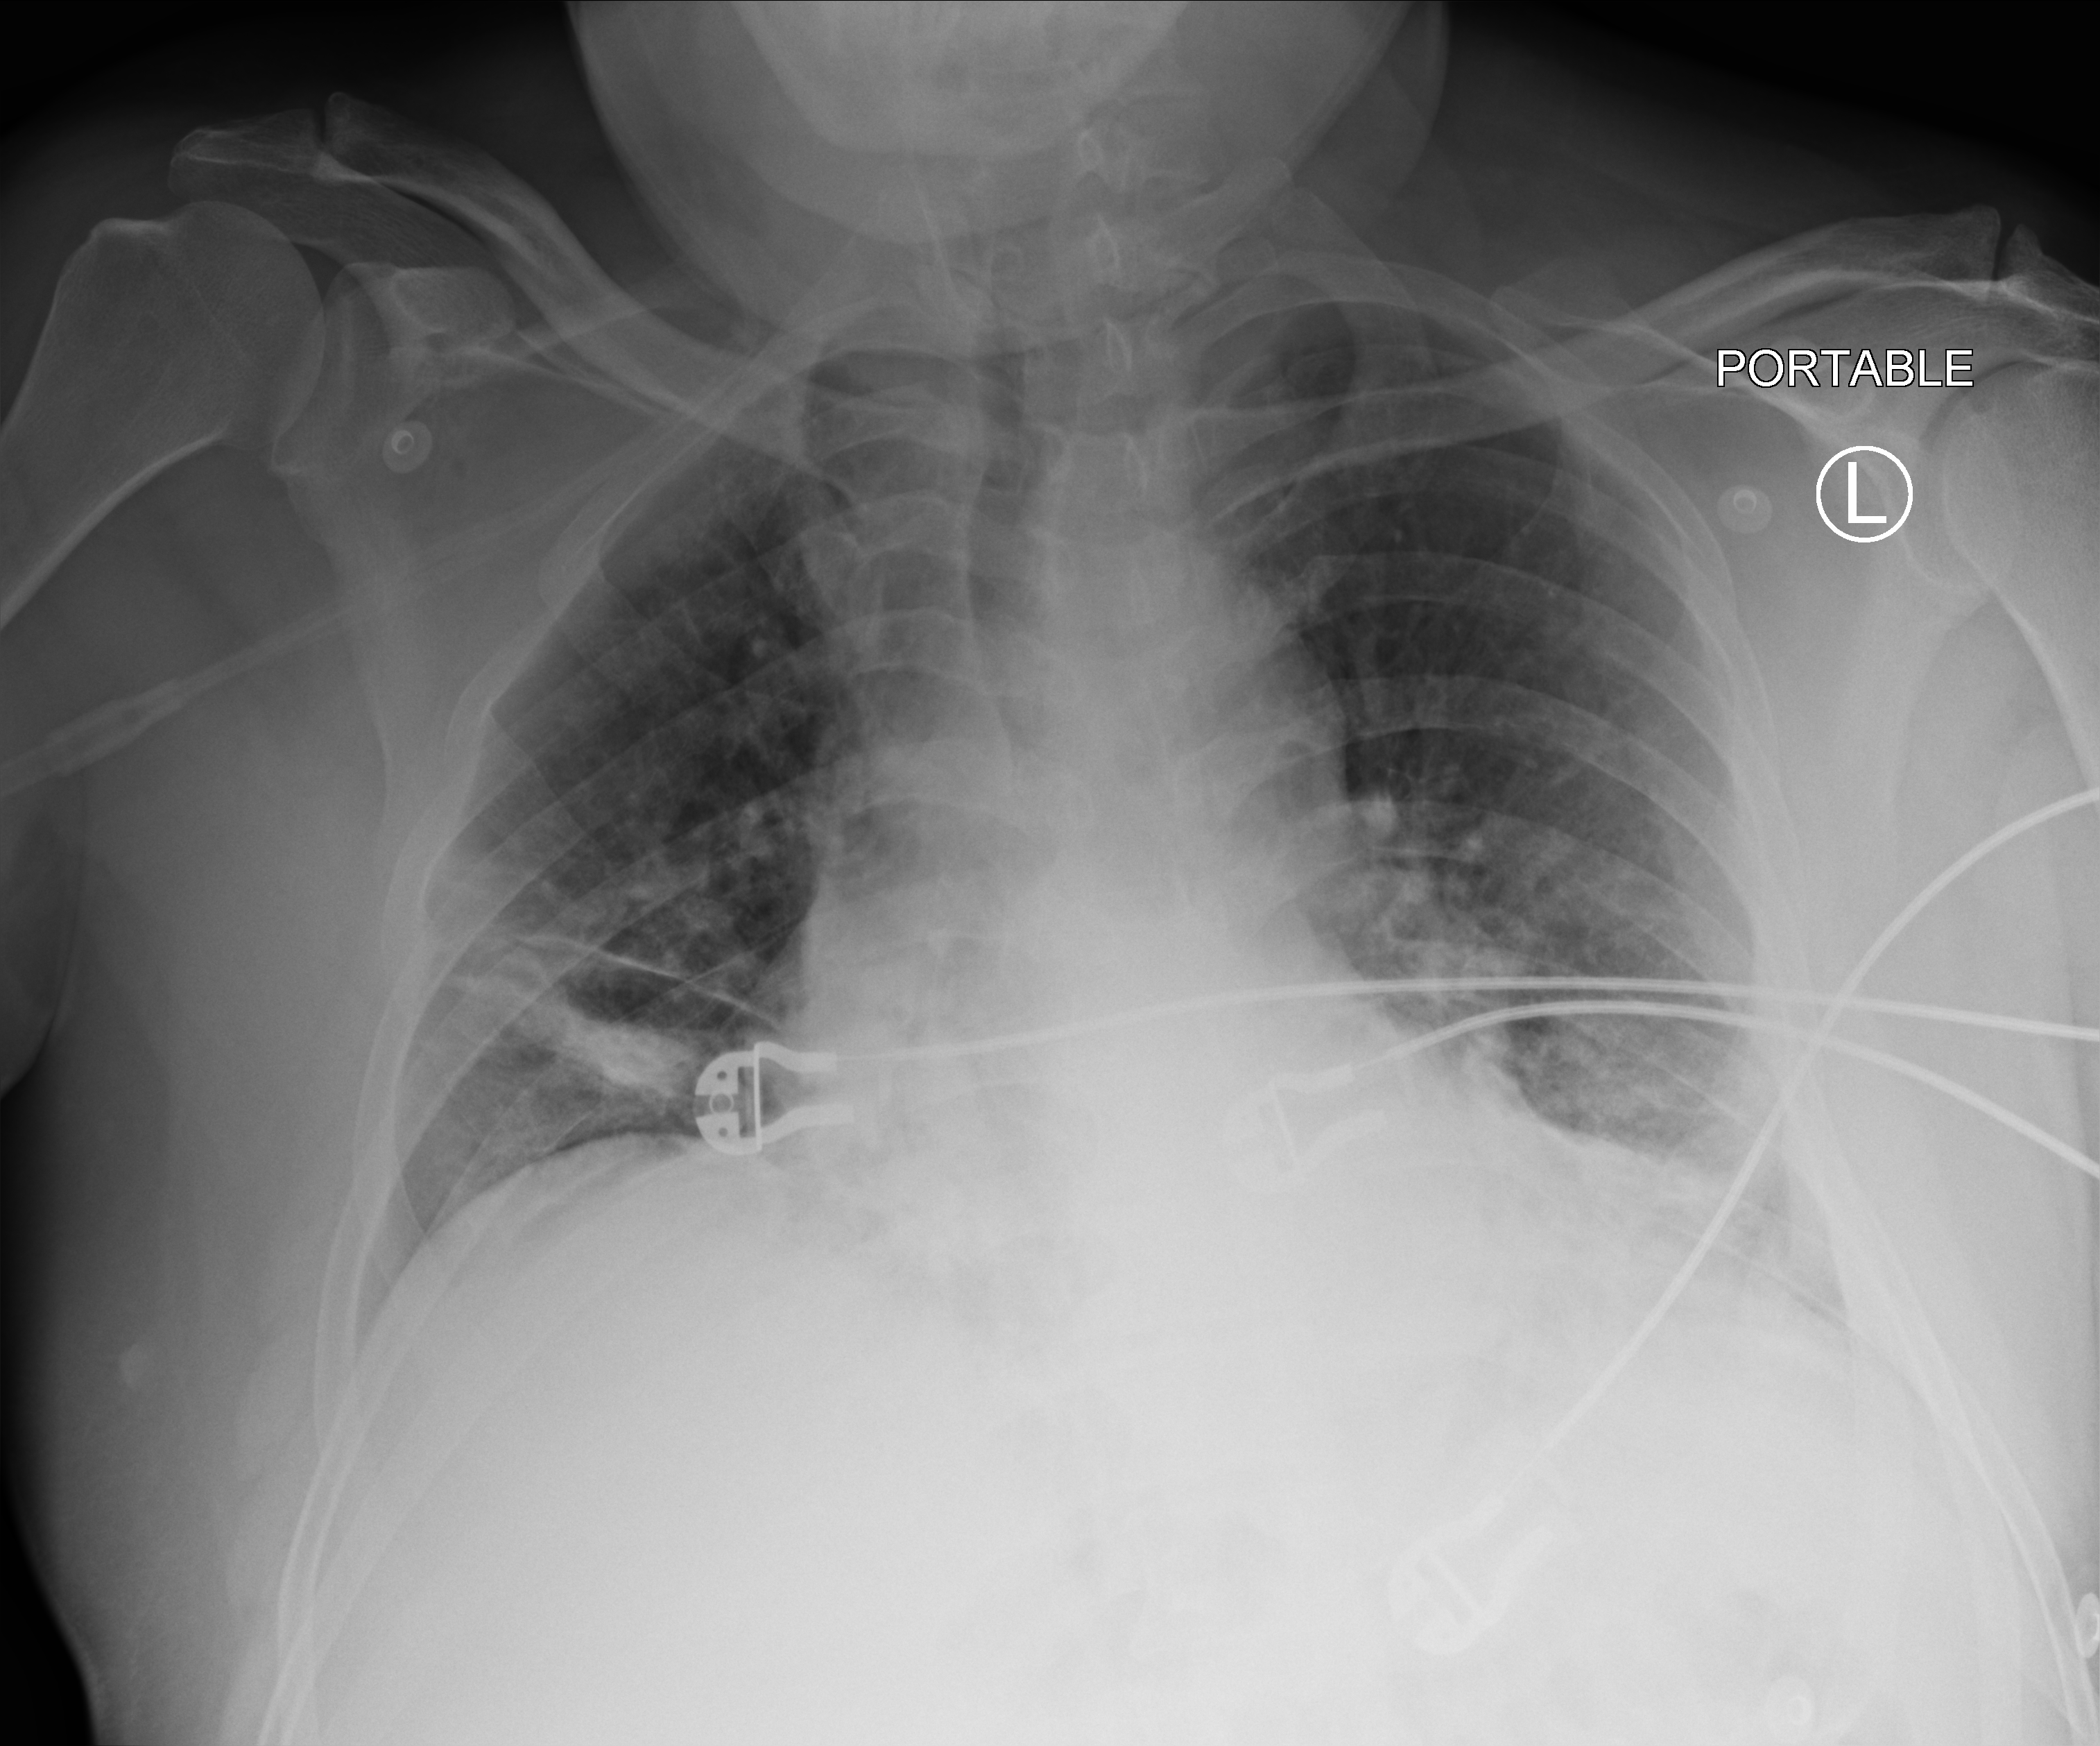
Chest X-ray, frontal view.
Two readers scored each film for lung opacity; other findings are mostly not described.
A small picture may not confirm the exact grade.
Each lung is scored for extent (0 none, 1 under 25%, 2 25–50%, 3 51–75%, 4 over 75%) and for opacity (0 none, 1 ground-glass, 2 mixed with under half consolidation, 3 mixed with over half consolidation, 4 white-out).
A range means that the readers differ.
Right lung extent 1, opacity 2; left lung extent 1, opacity 1–2. Mean totals: extent 2 of 8, opacity 3.5 of 8.